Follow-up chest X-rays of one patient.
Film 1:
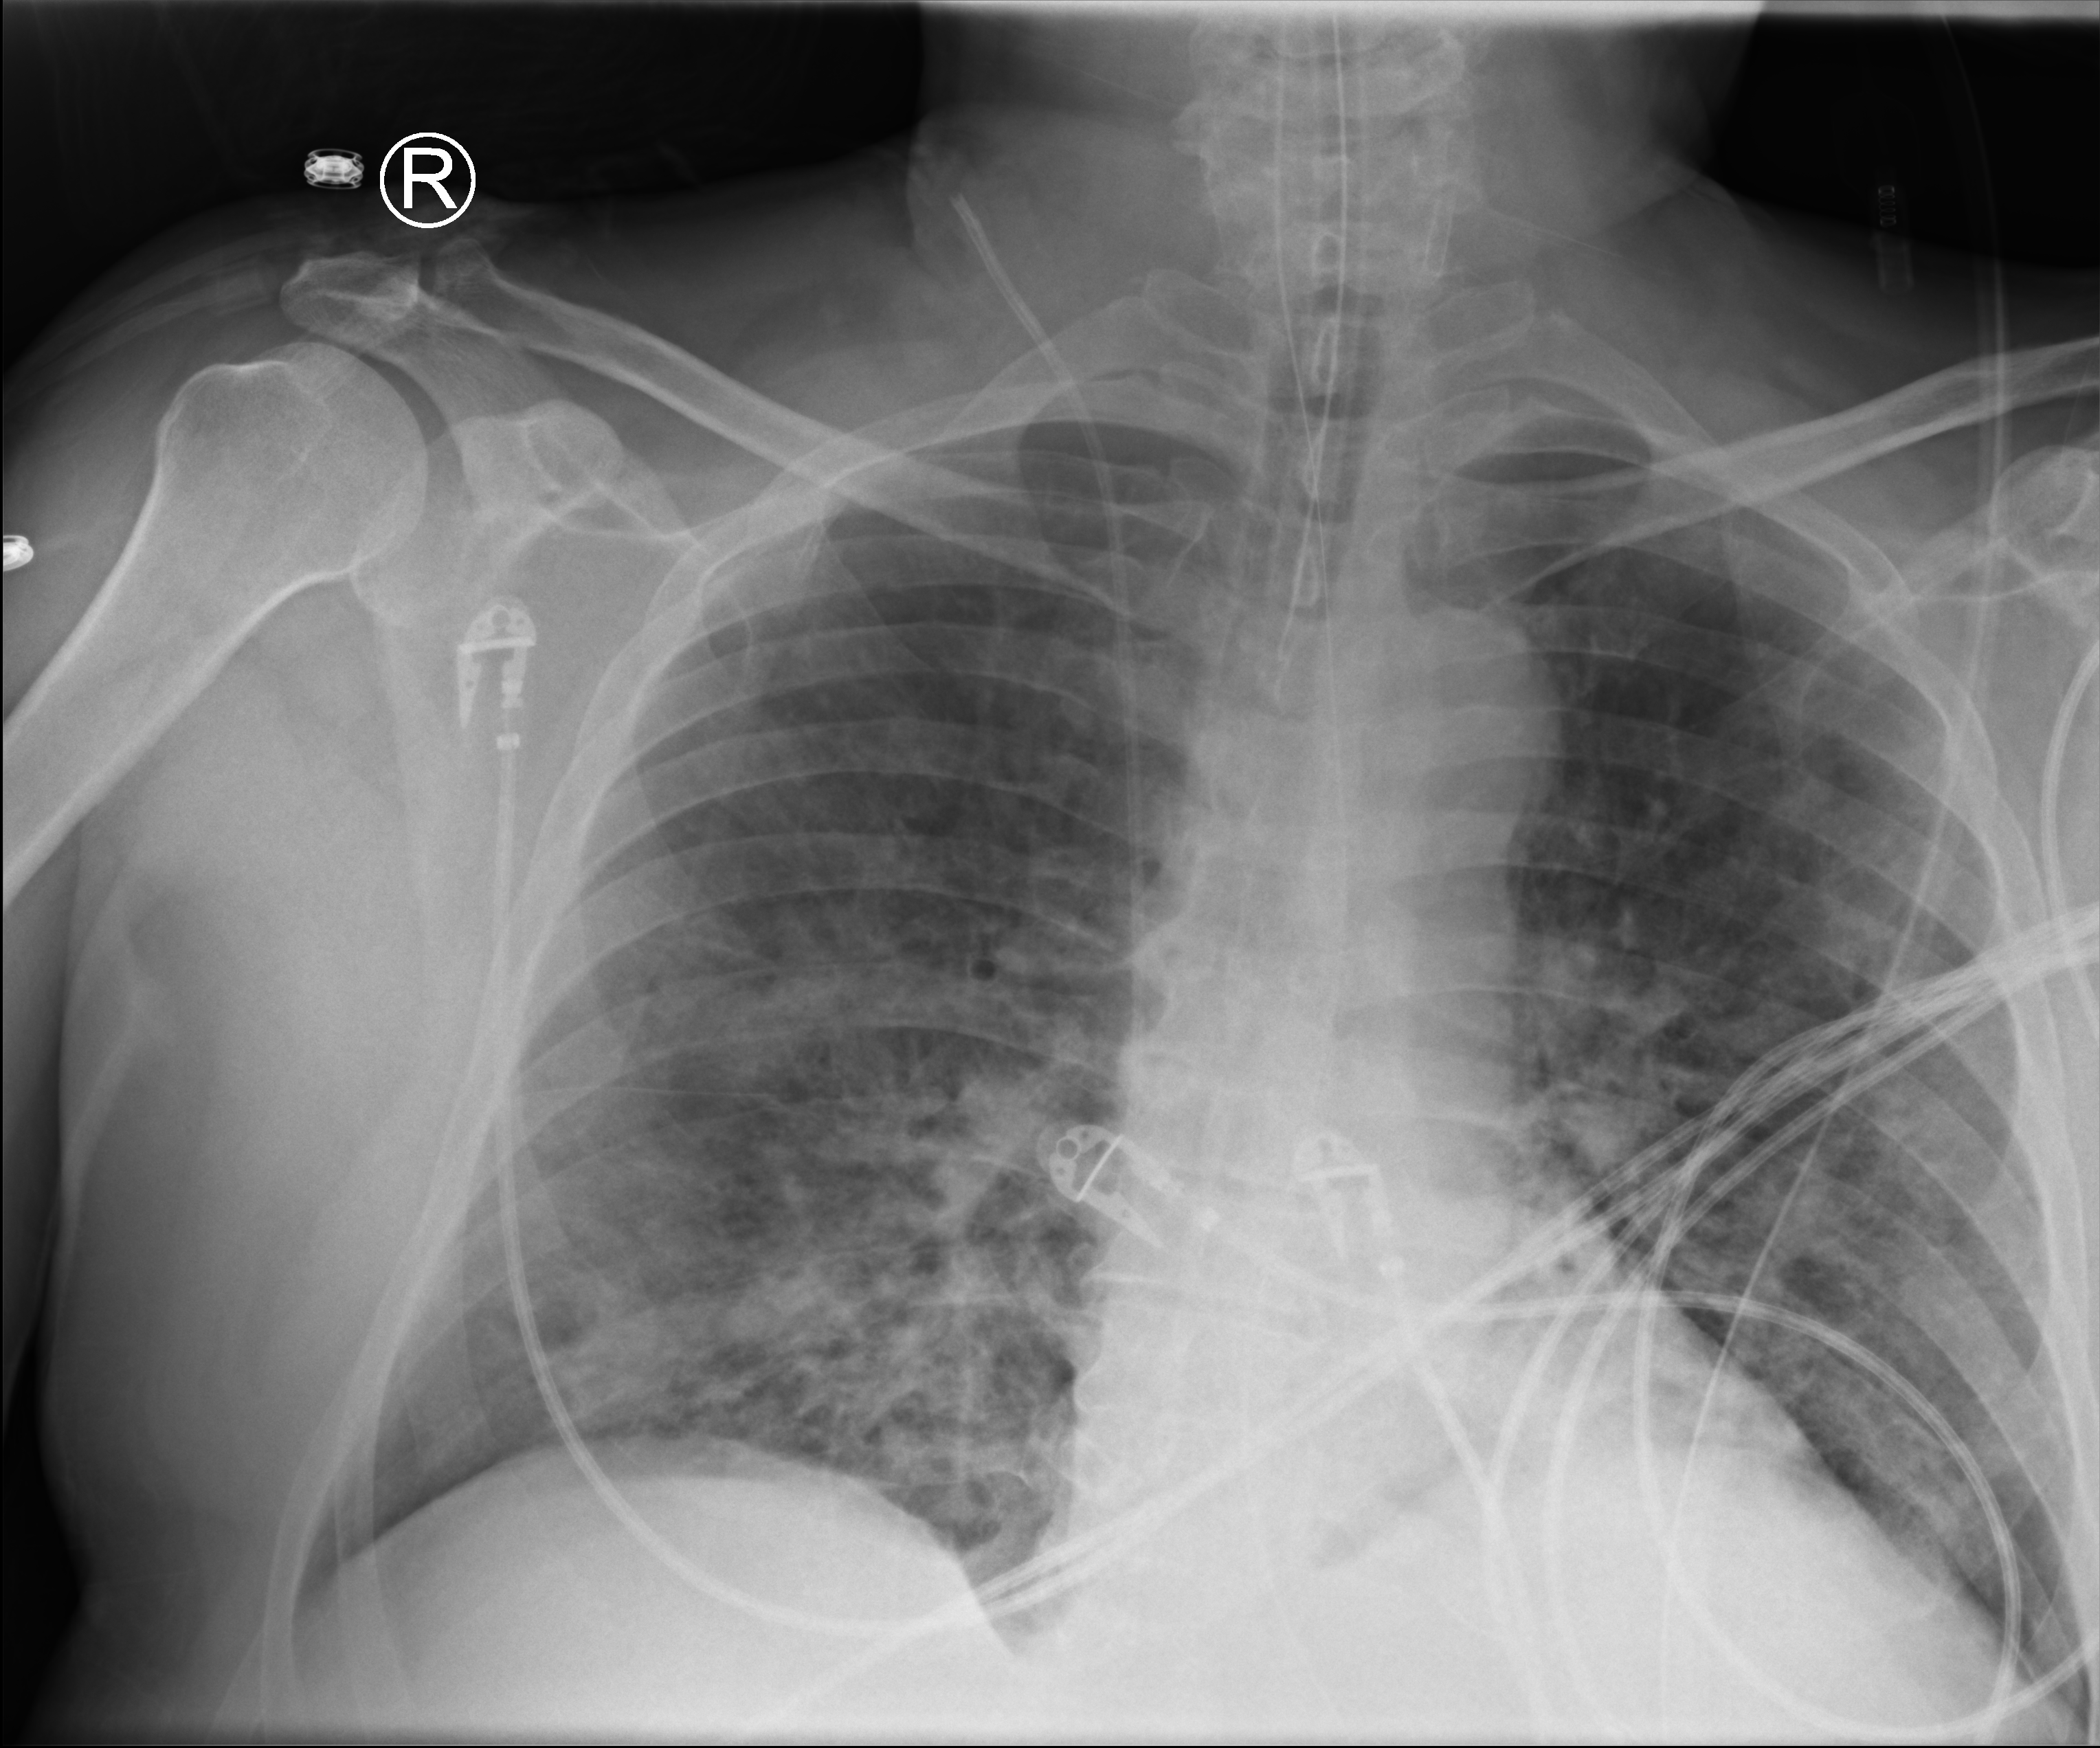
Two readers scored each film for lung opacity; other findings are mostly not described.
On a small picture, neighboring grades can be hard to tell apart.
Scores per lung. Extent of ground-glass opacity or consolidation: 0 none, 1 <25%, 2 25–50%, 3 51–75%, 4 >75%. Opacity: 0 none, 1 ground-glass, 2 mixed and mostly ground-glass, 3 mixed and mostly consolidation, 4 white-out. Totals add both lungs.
Reader 1: extent right 4, left 3 (total 7); opacity right 2, left 2 (total 4).
Reader 2: extent right 4, left 4 (total 8); opacity right 2, left 2 (total 4).
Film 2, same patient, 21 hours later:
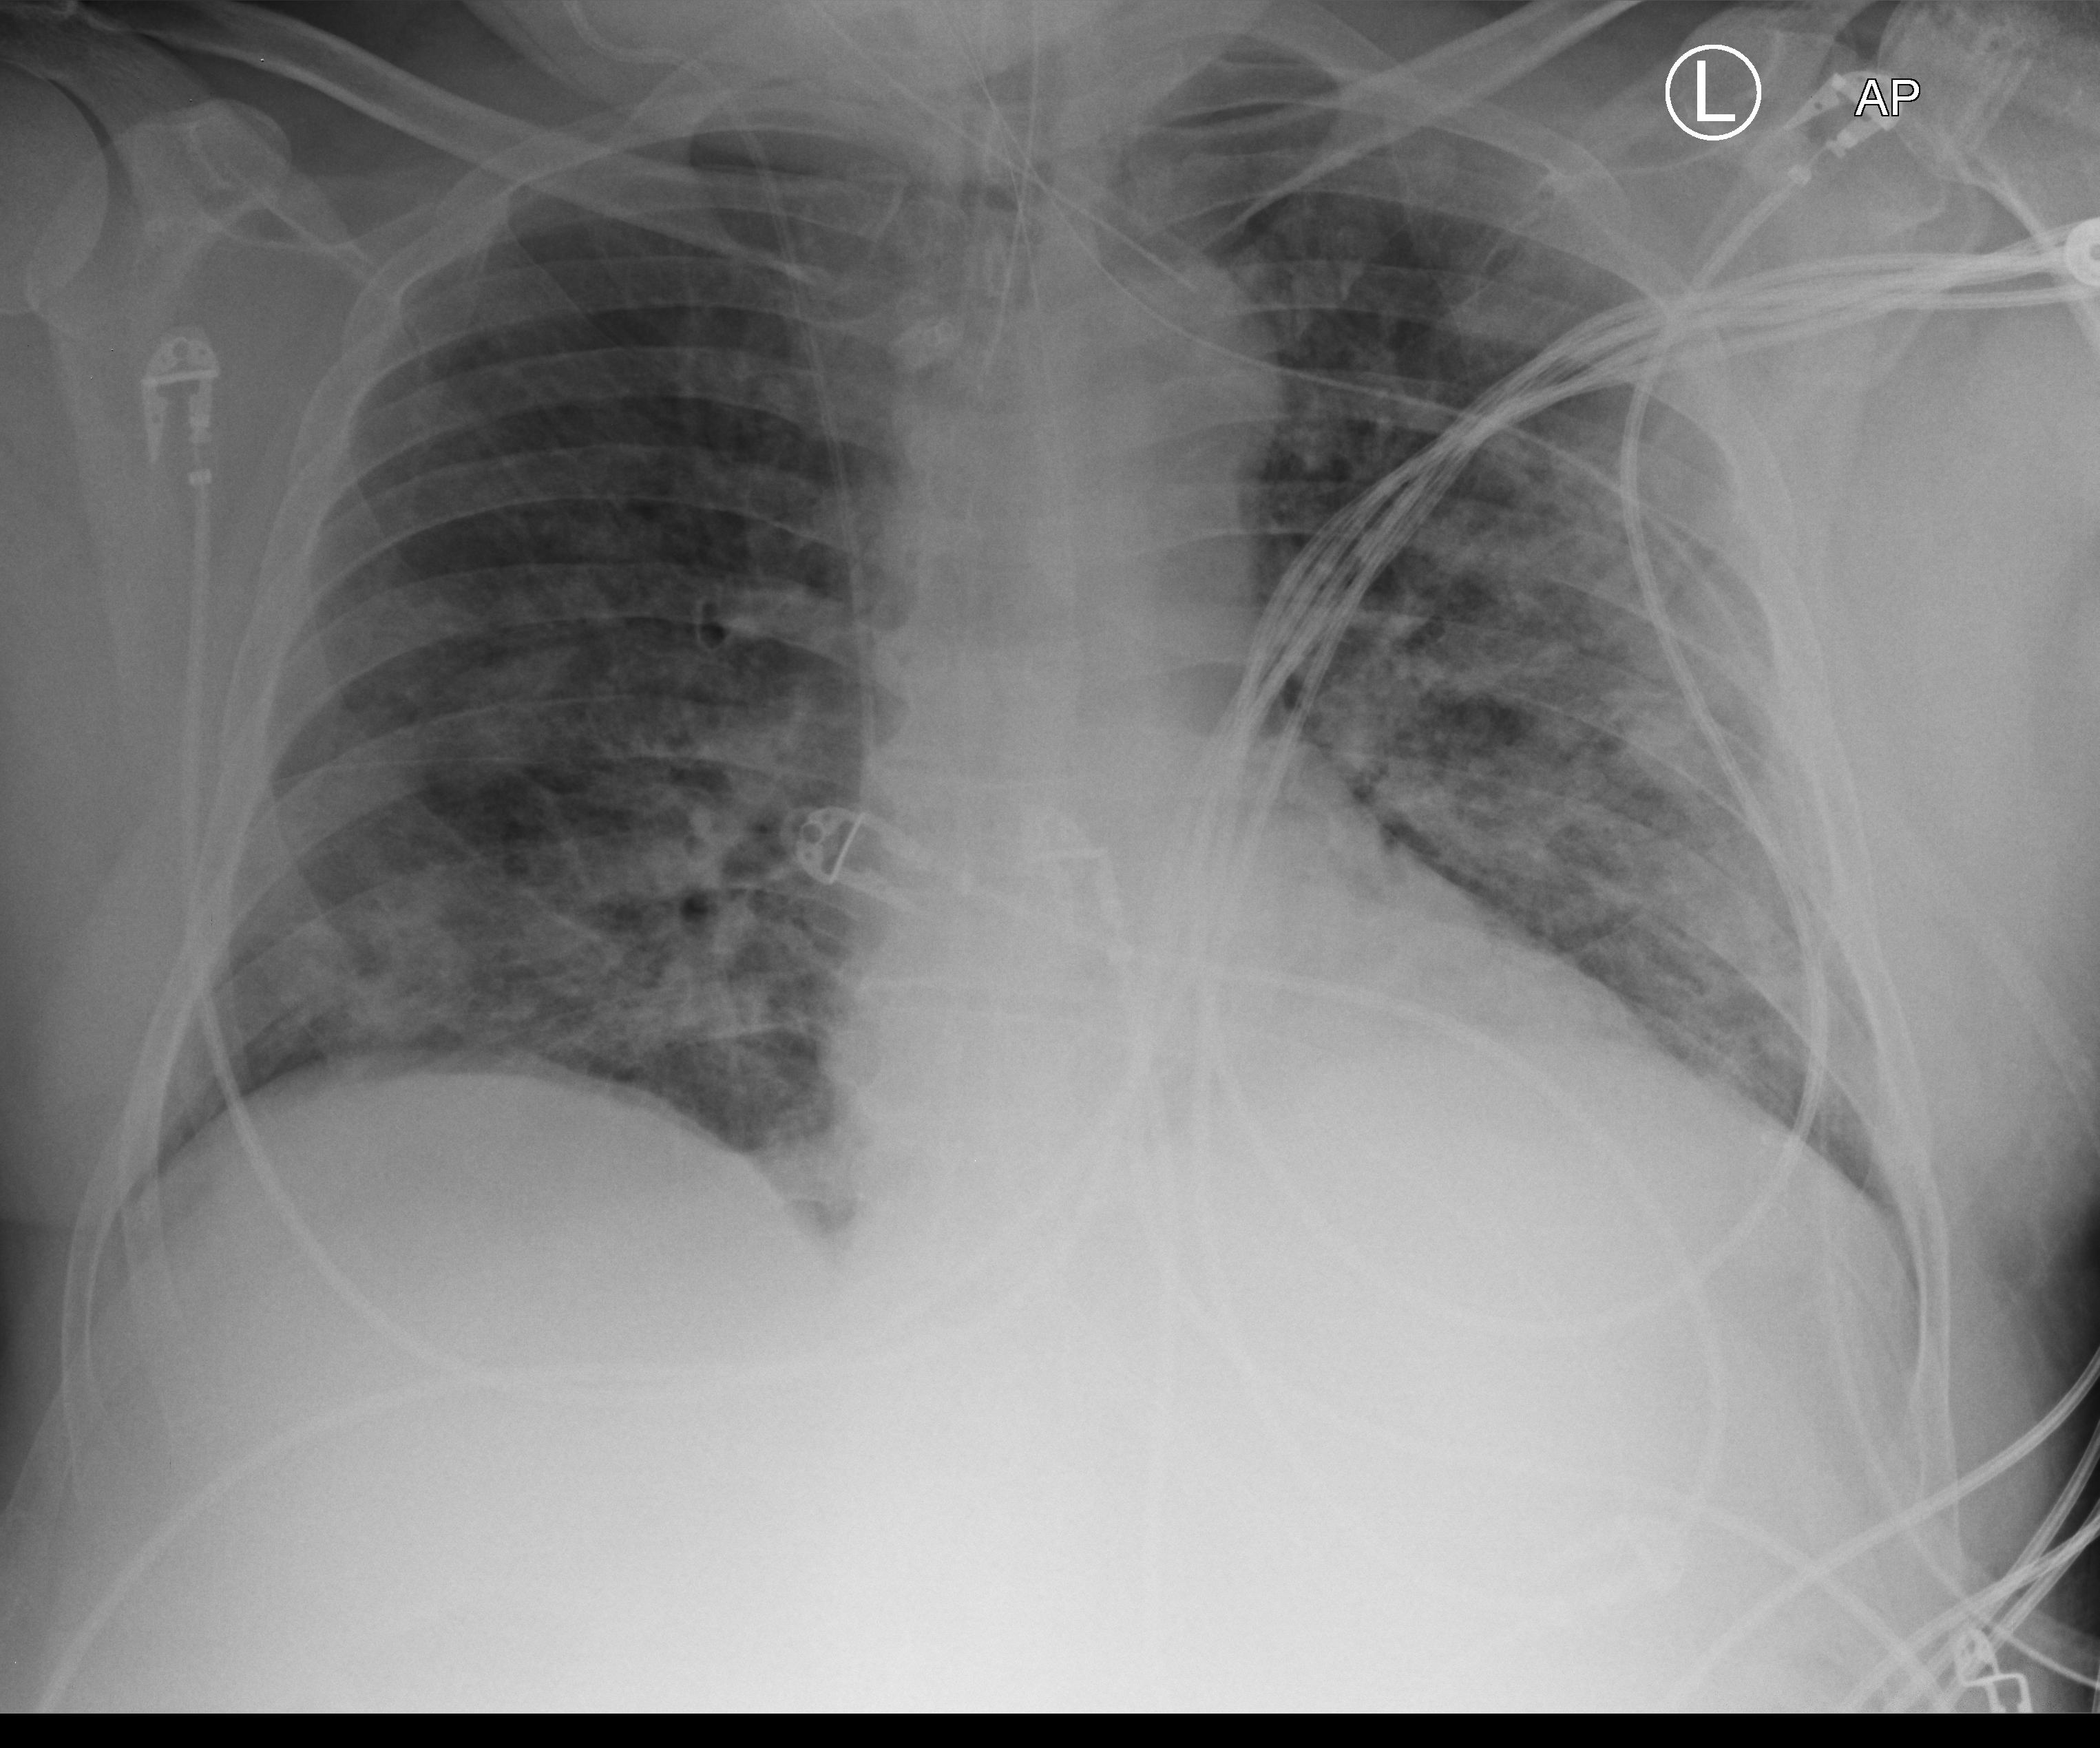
Reader 1: extent right 4, left 4 (total 8); opacity right 2, left 2 (total 4).
Reader 2: extent right 3, left 4 (total 7); opacity right 2, left 2 (total 4).
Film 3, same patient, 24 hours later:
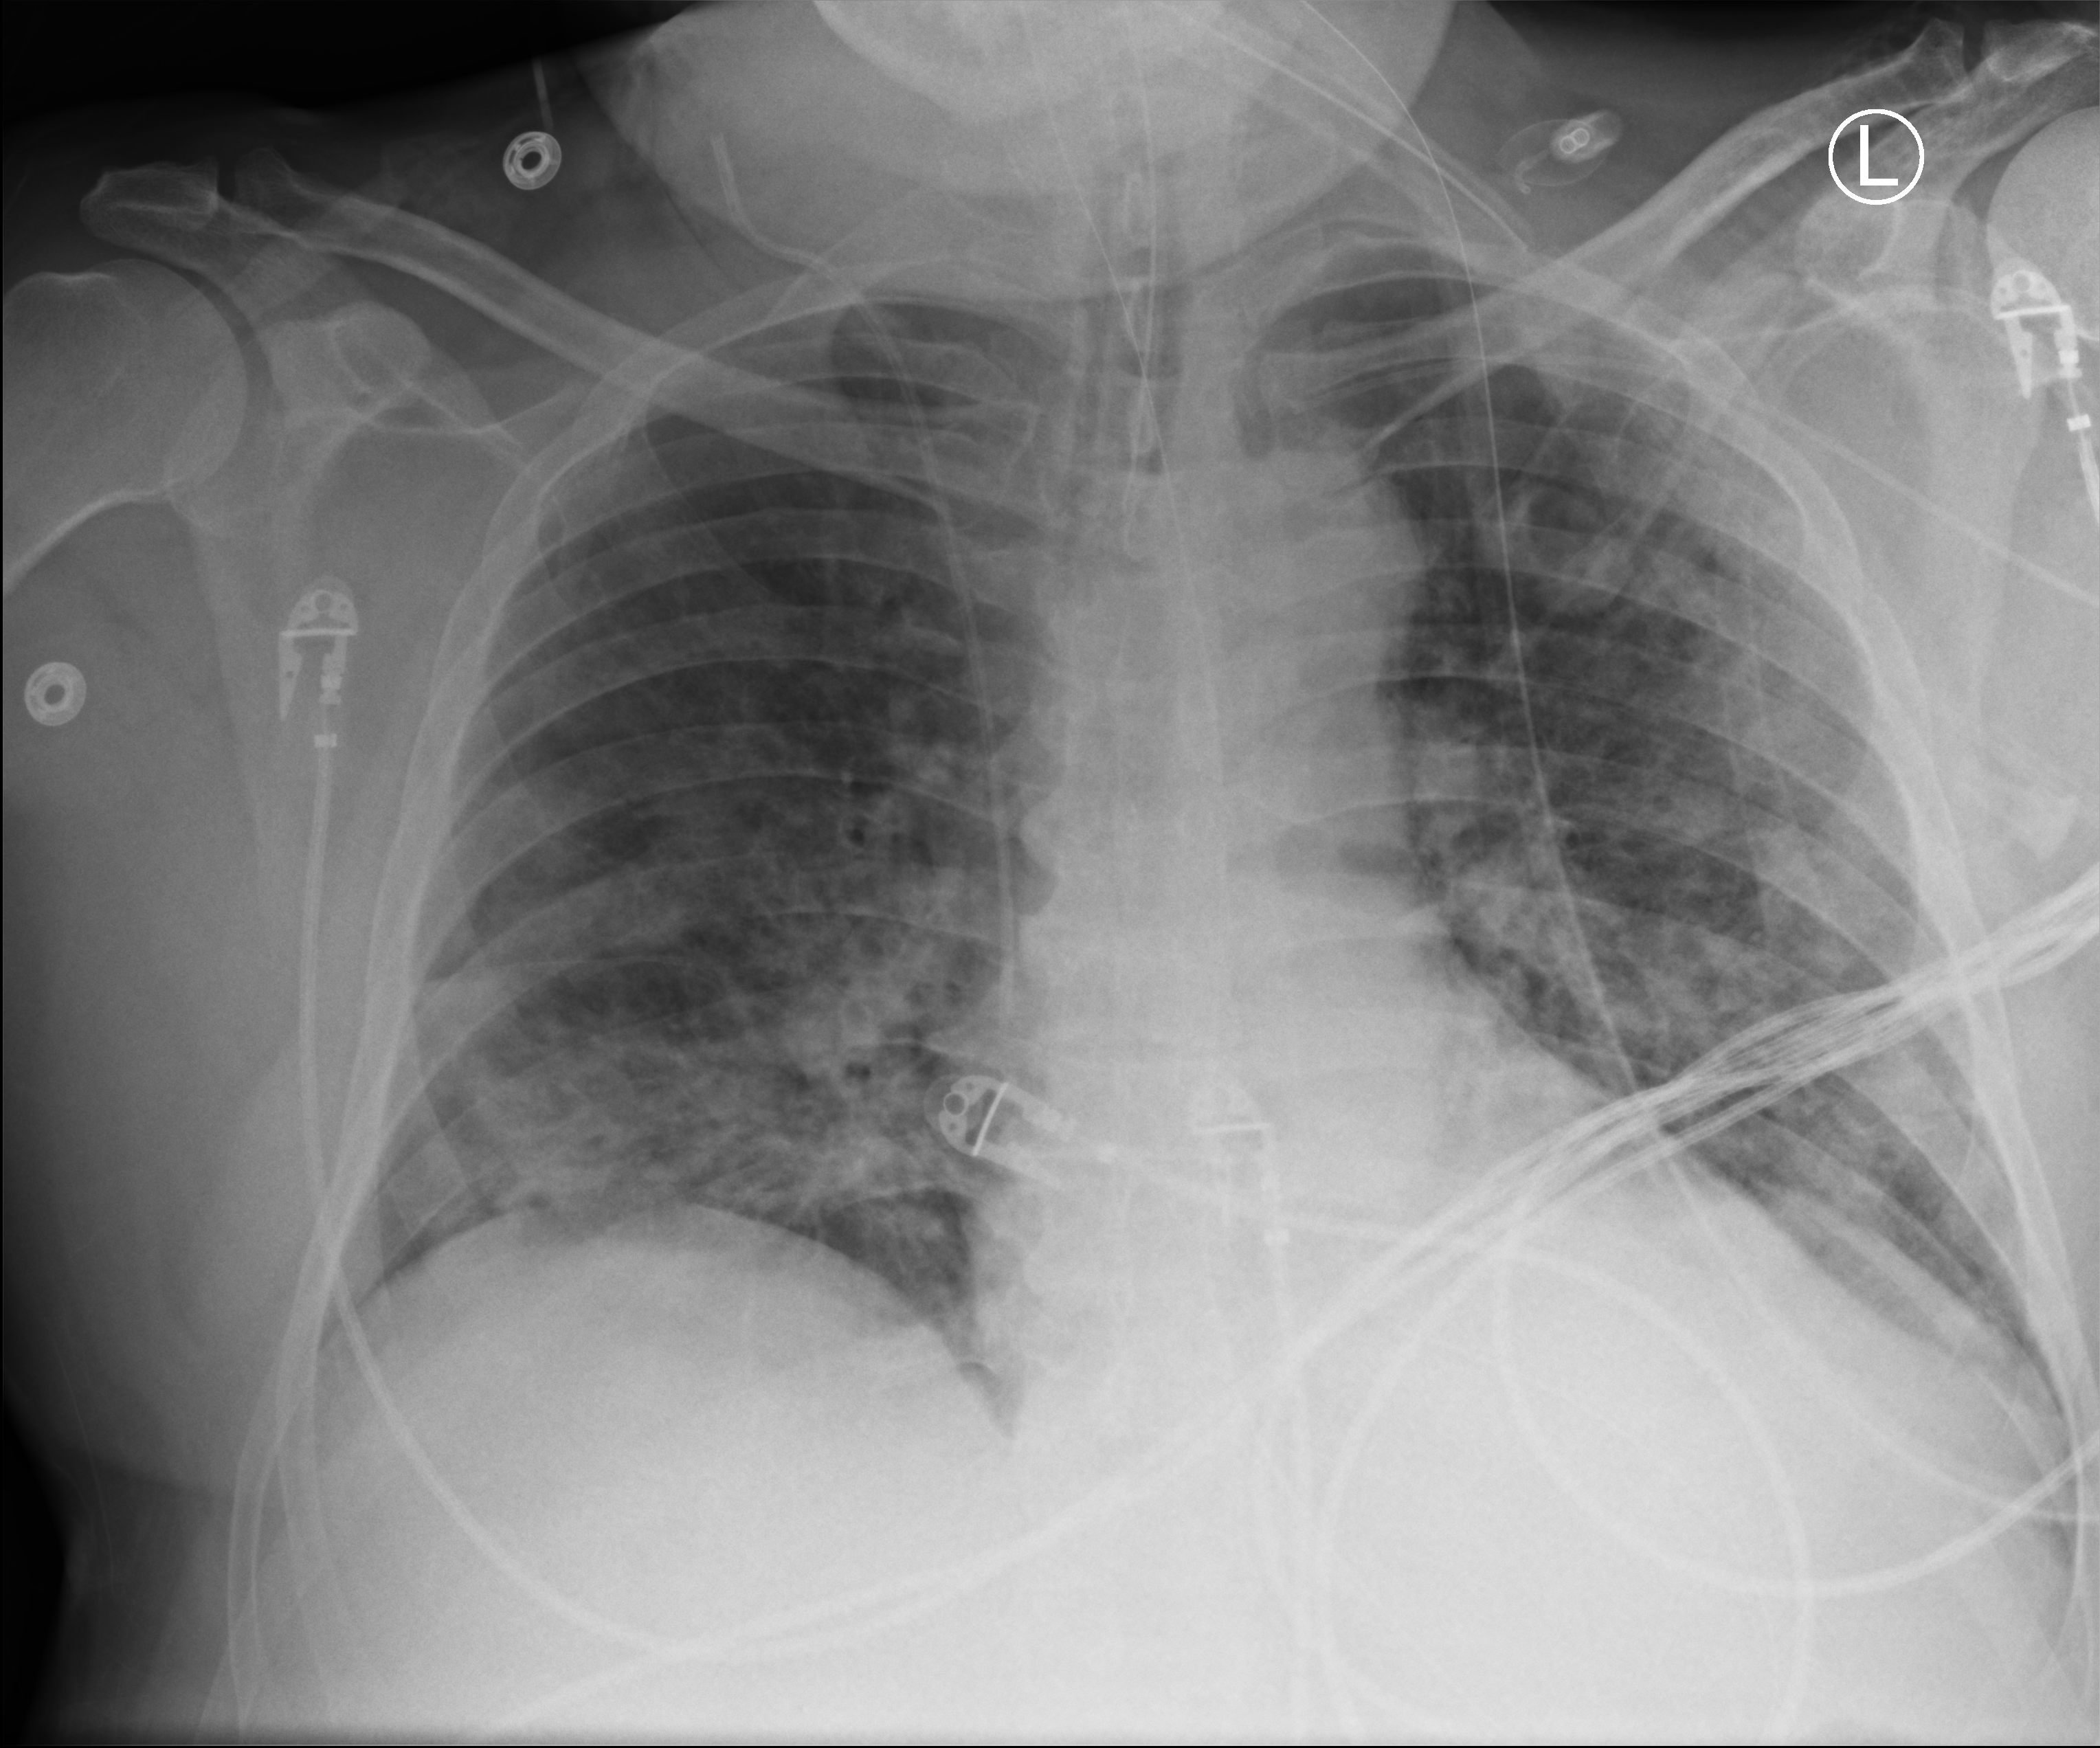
Reader 1: extent right 3, left 4 (total 7); opacity right 2, left 2 (total 4).
Reader 2: extent right 3, left 4 (total 7); opacity right 2, left 2 (total 4).
Mean total extent fell from 7.5 of 8 on the first film to 7 on the last.